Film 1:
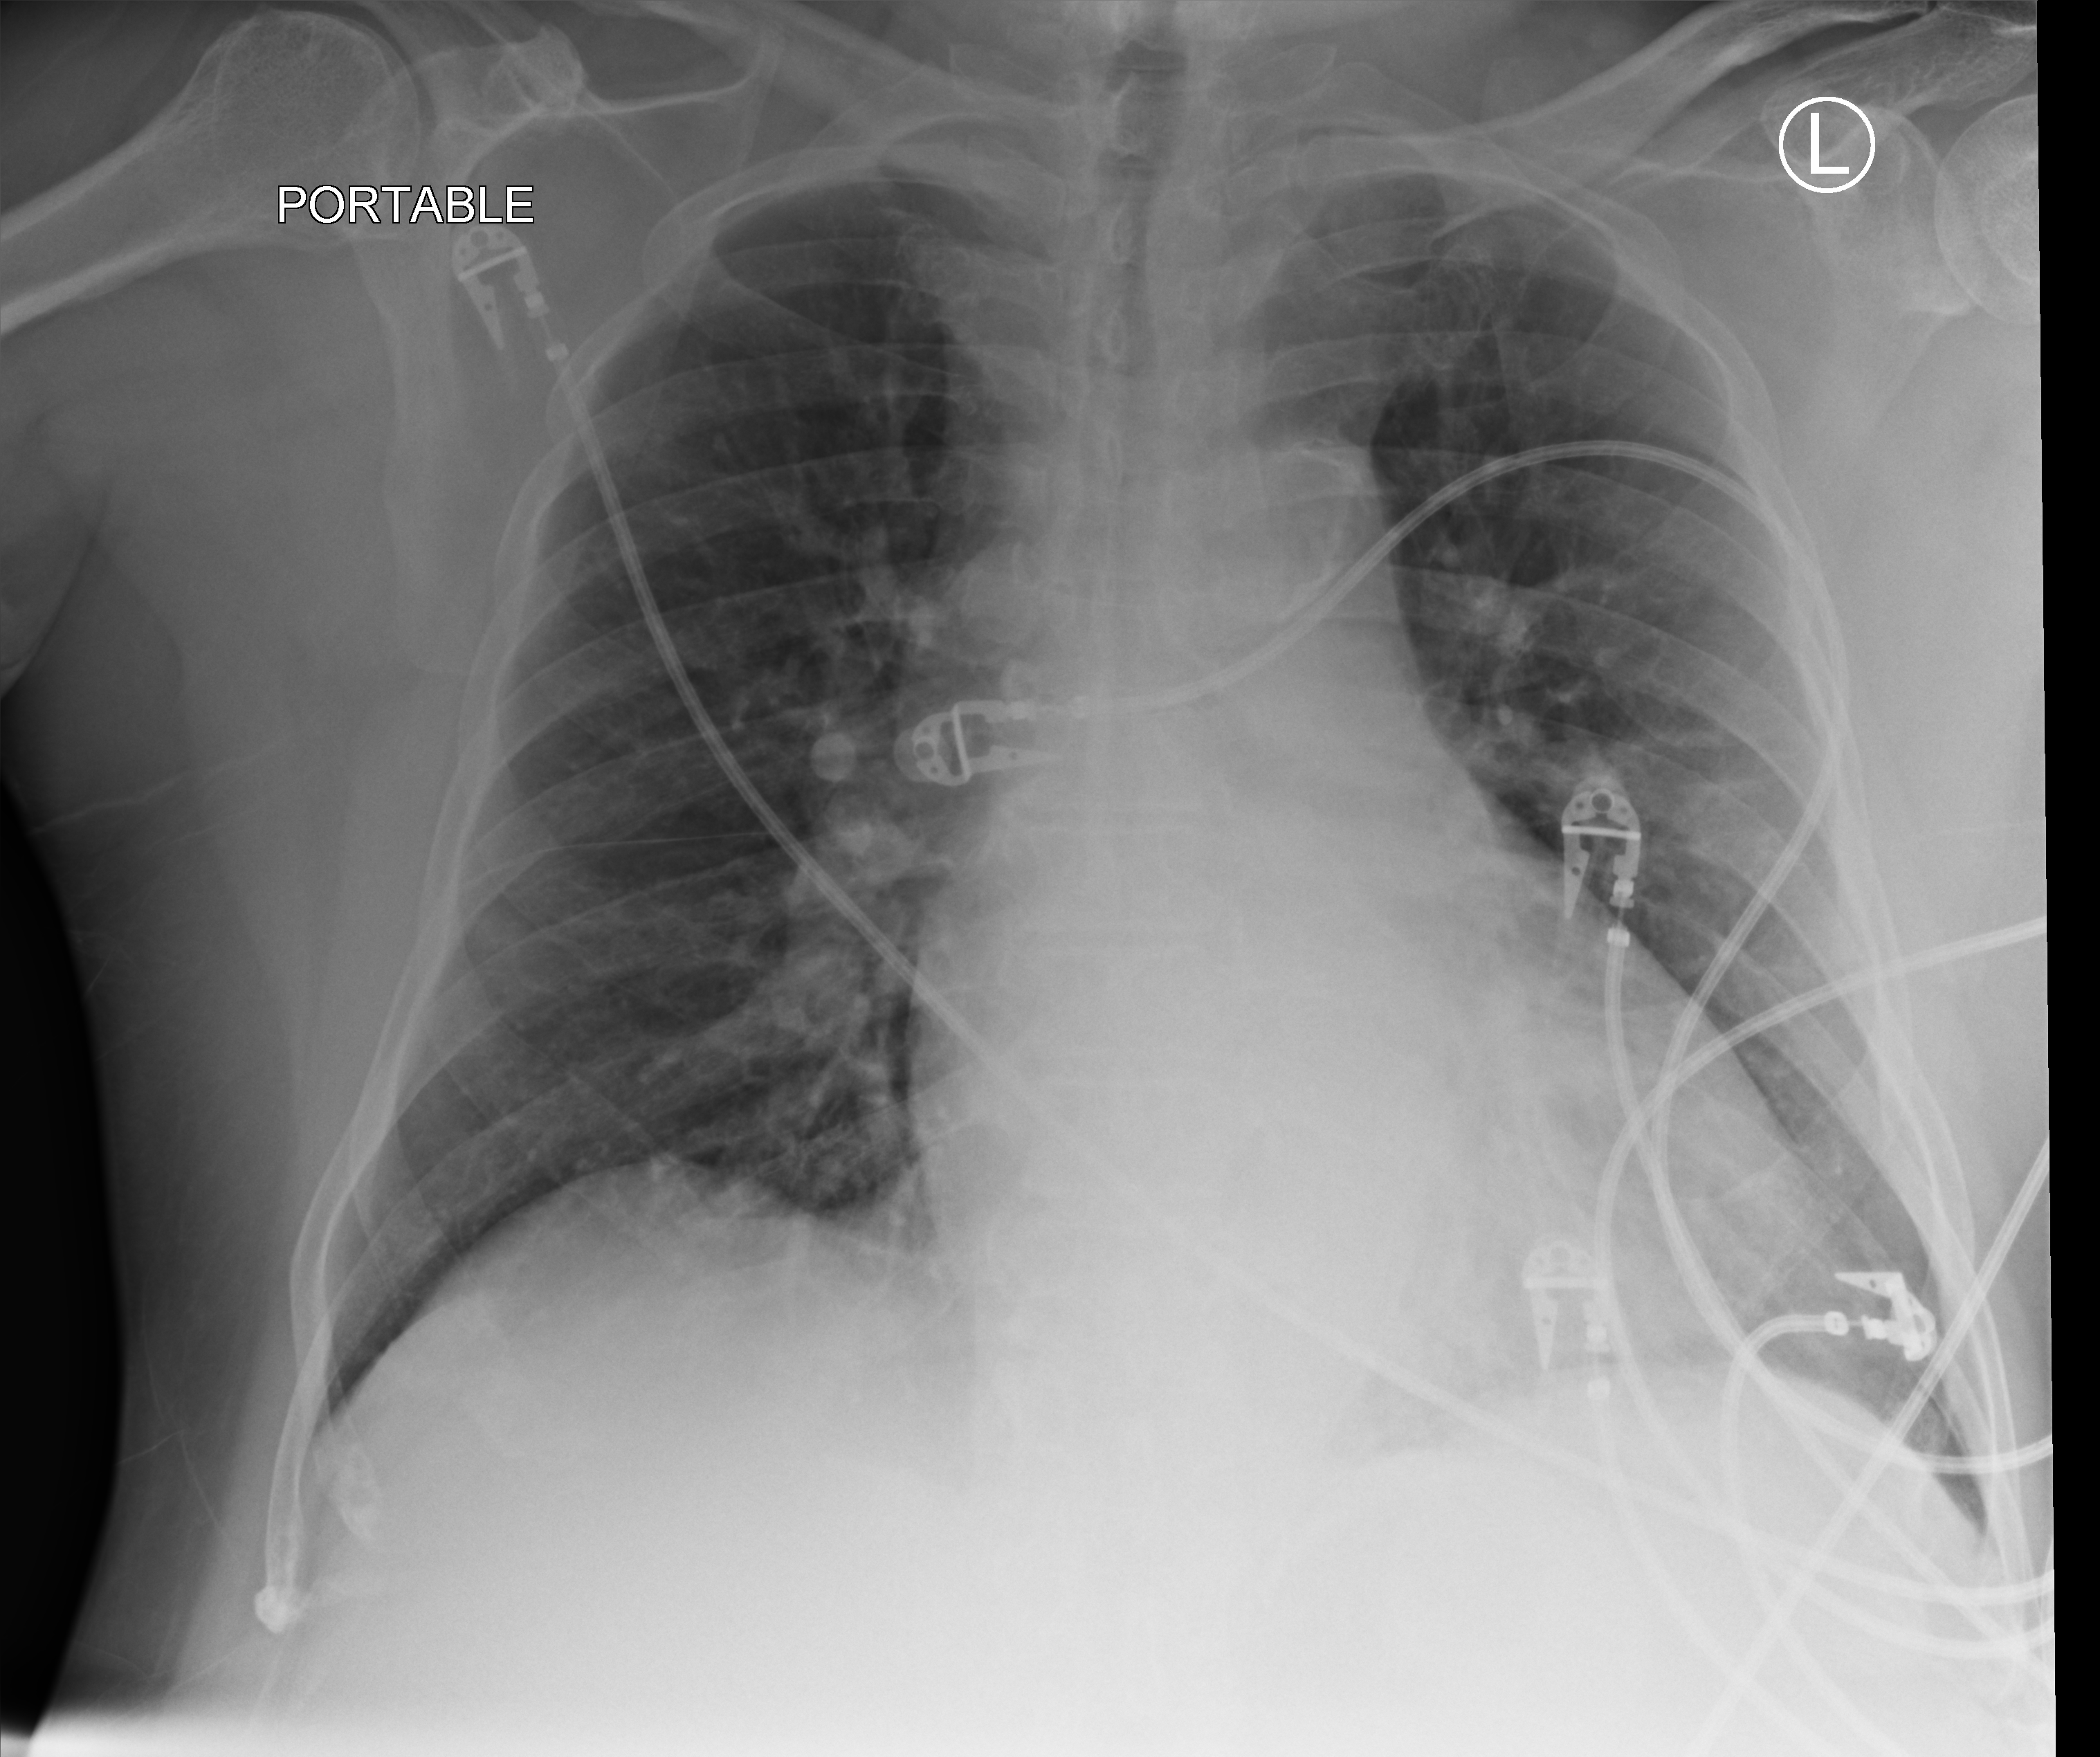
Frontal chest film.
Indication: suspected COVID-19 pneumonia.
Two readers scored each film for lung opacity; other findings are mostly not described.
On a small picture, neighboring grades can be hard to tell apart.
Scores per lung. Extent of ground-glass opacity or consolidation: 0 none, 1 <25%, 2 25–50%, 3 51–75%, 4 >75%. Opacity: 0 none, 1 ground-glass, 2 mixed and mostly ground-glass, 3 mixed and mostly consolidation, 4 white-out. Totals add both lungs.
Reader 1: extent right 0, left 0 (total 0); opacity right 0, left 0 (total 0).
Reader 2: extent right 0, left 0 (total 0); opacity right 0, left 0 (total 0).
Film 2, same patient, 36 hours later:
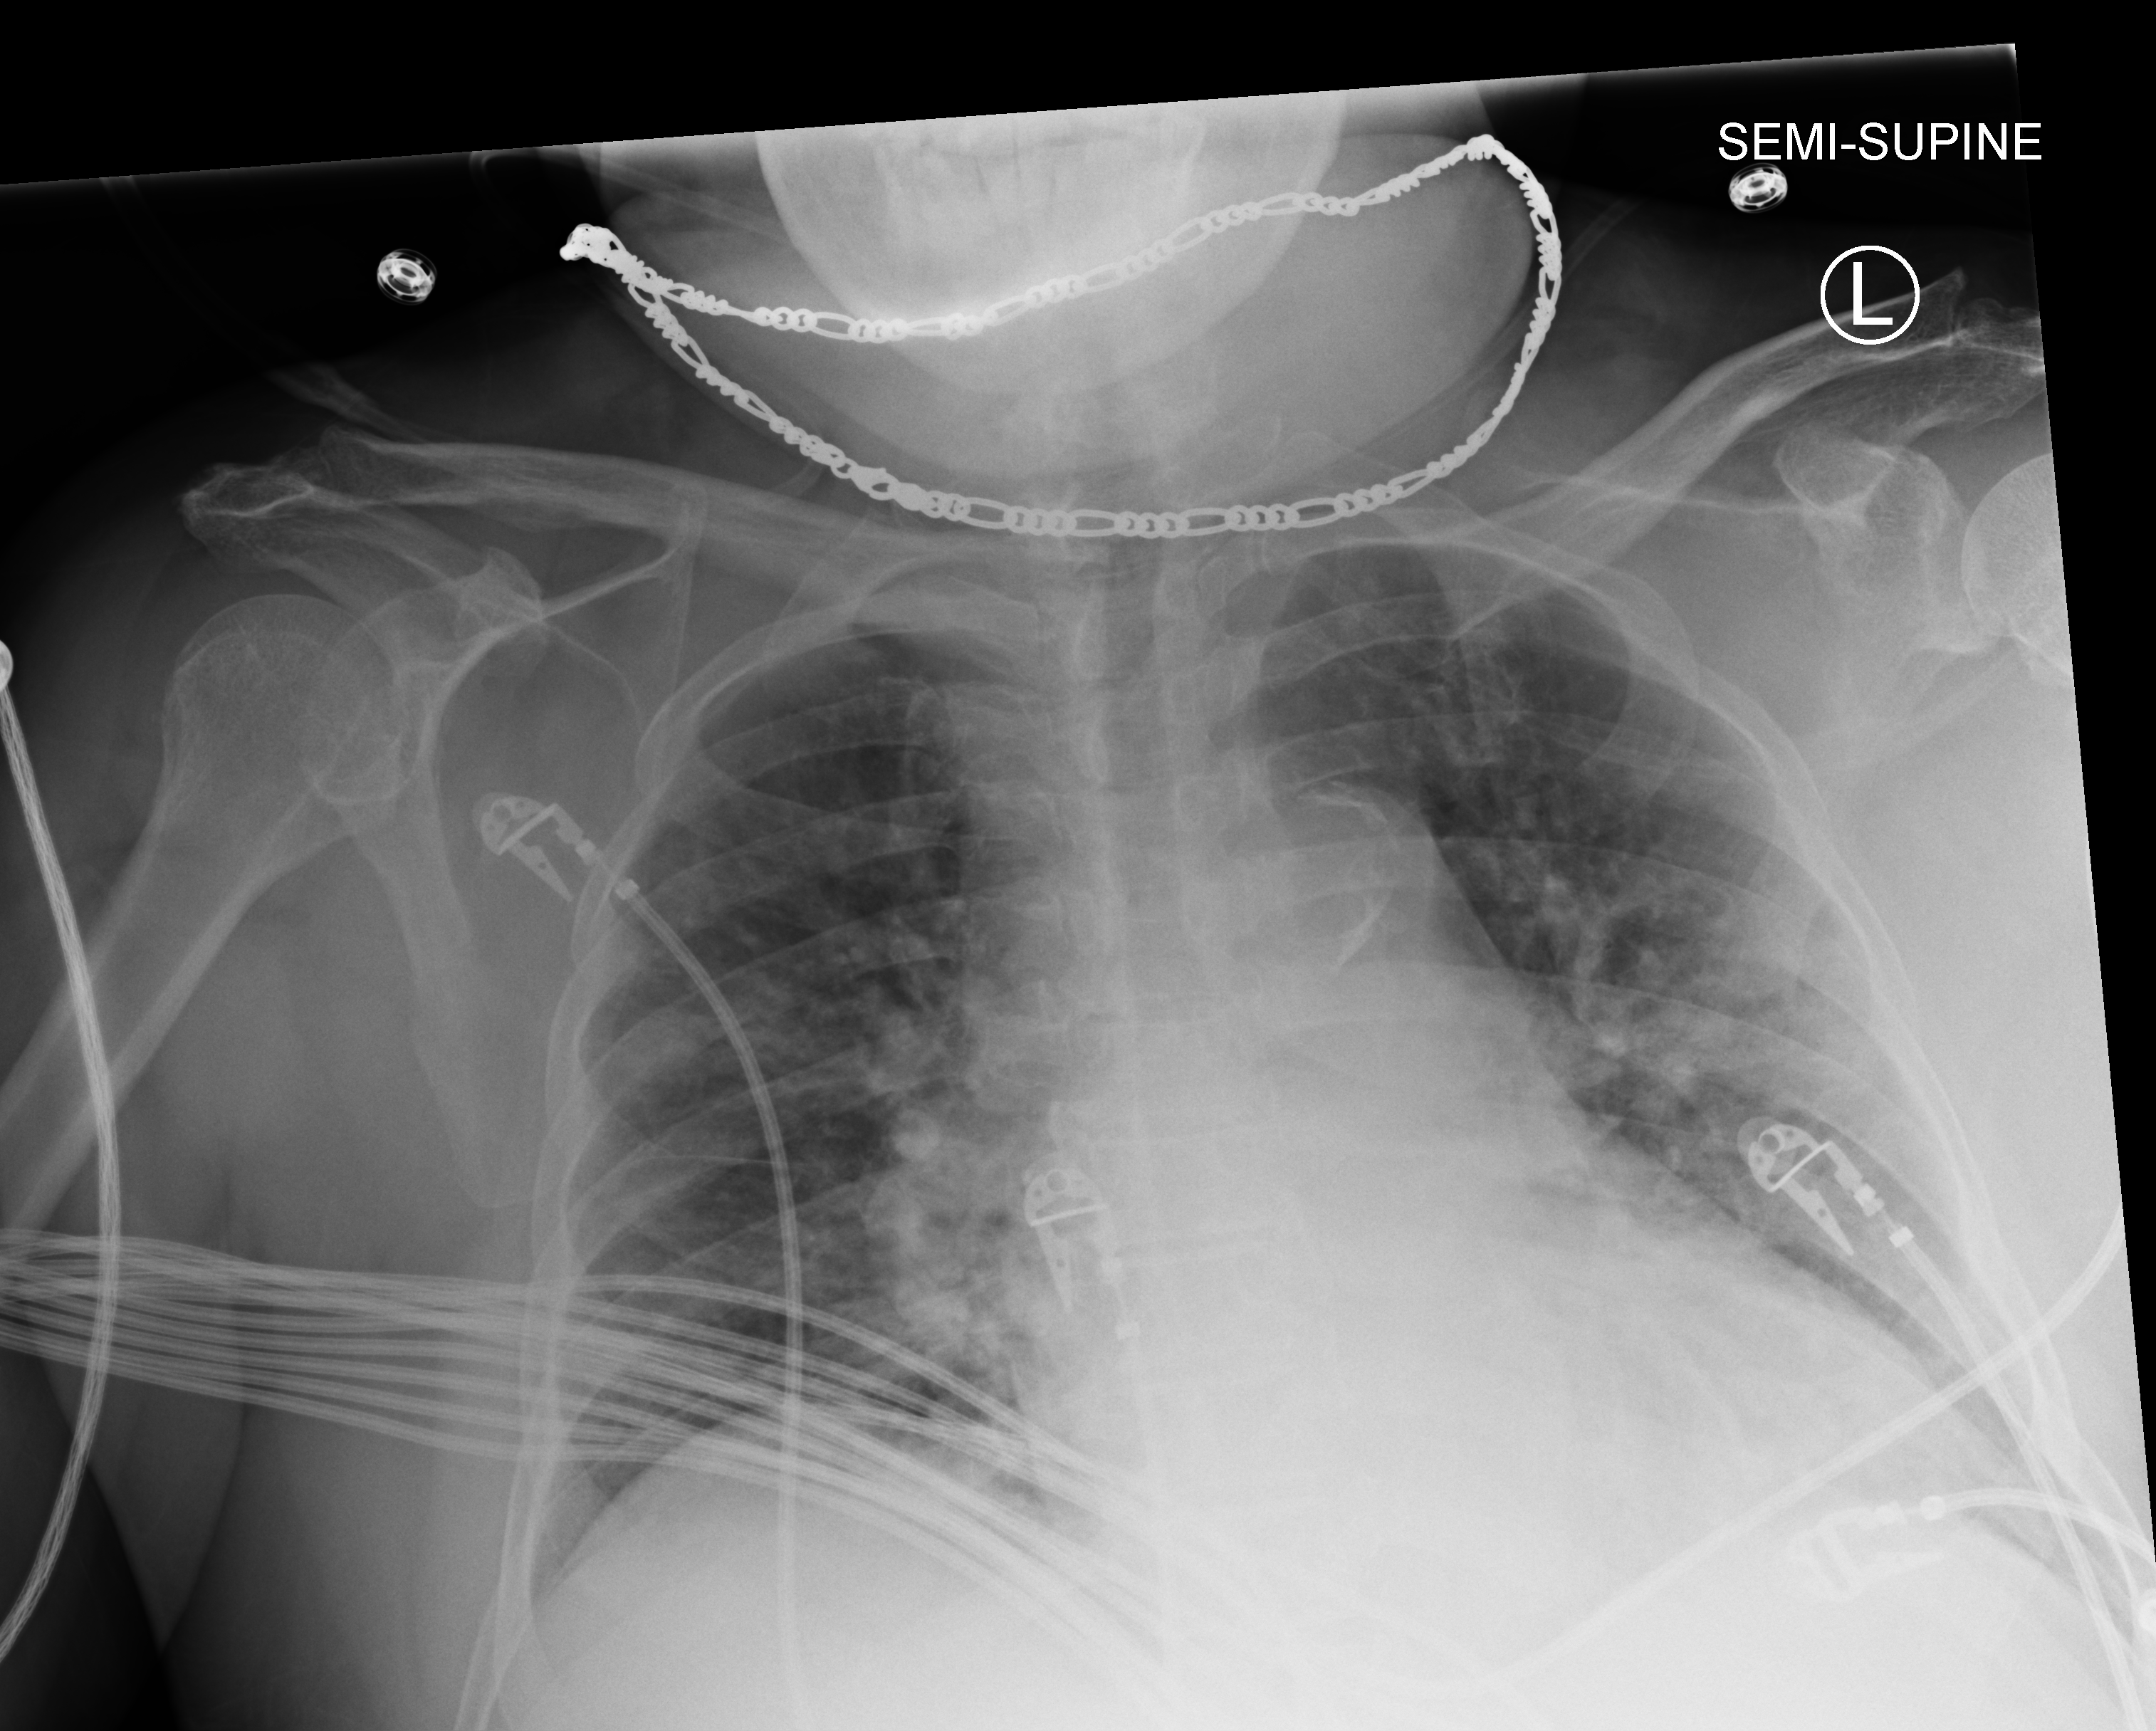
Reader 1: extent right 2, left 2 (total 4); opacity right 2, left 3 (total 5).
Reader 2: extent right 2, left 2 (total 4); opacity right 2, left 2 (total 4).
Mean total extent rose from 0 of 8 on the first film to 4 on the last.